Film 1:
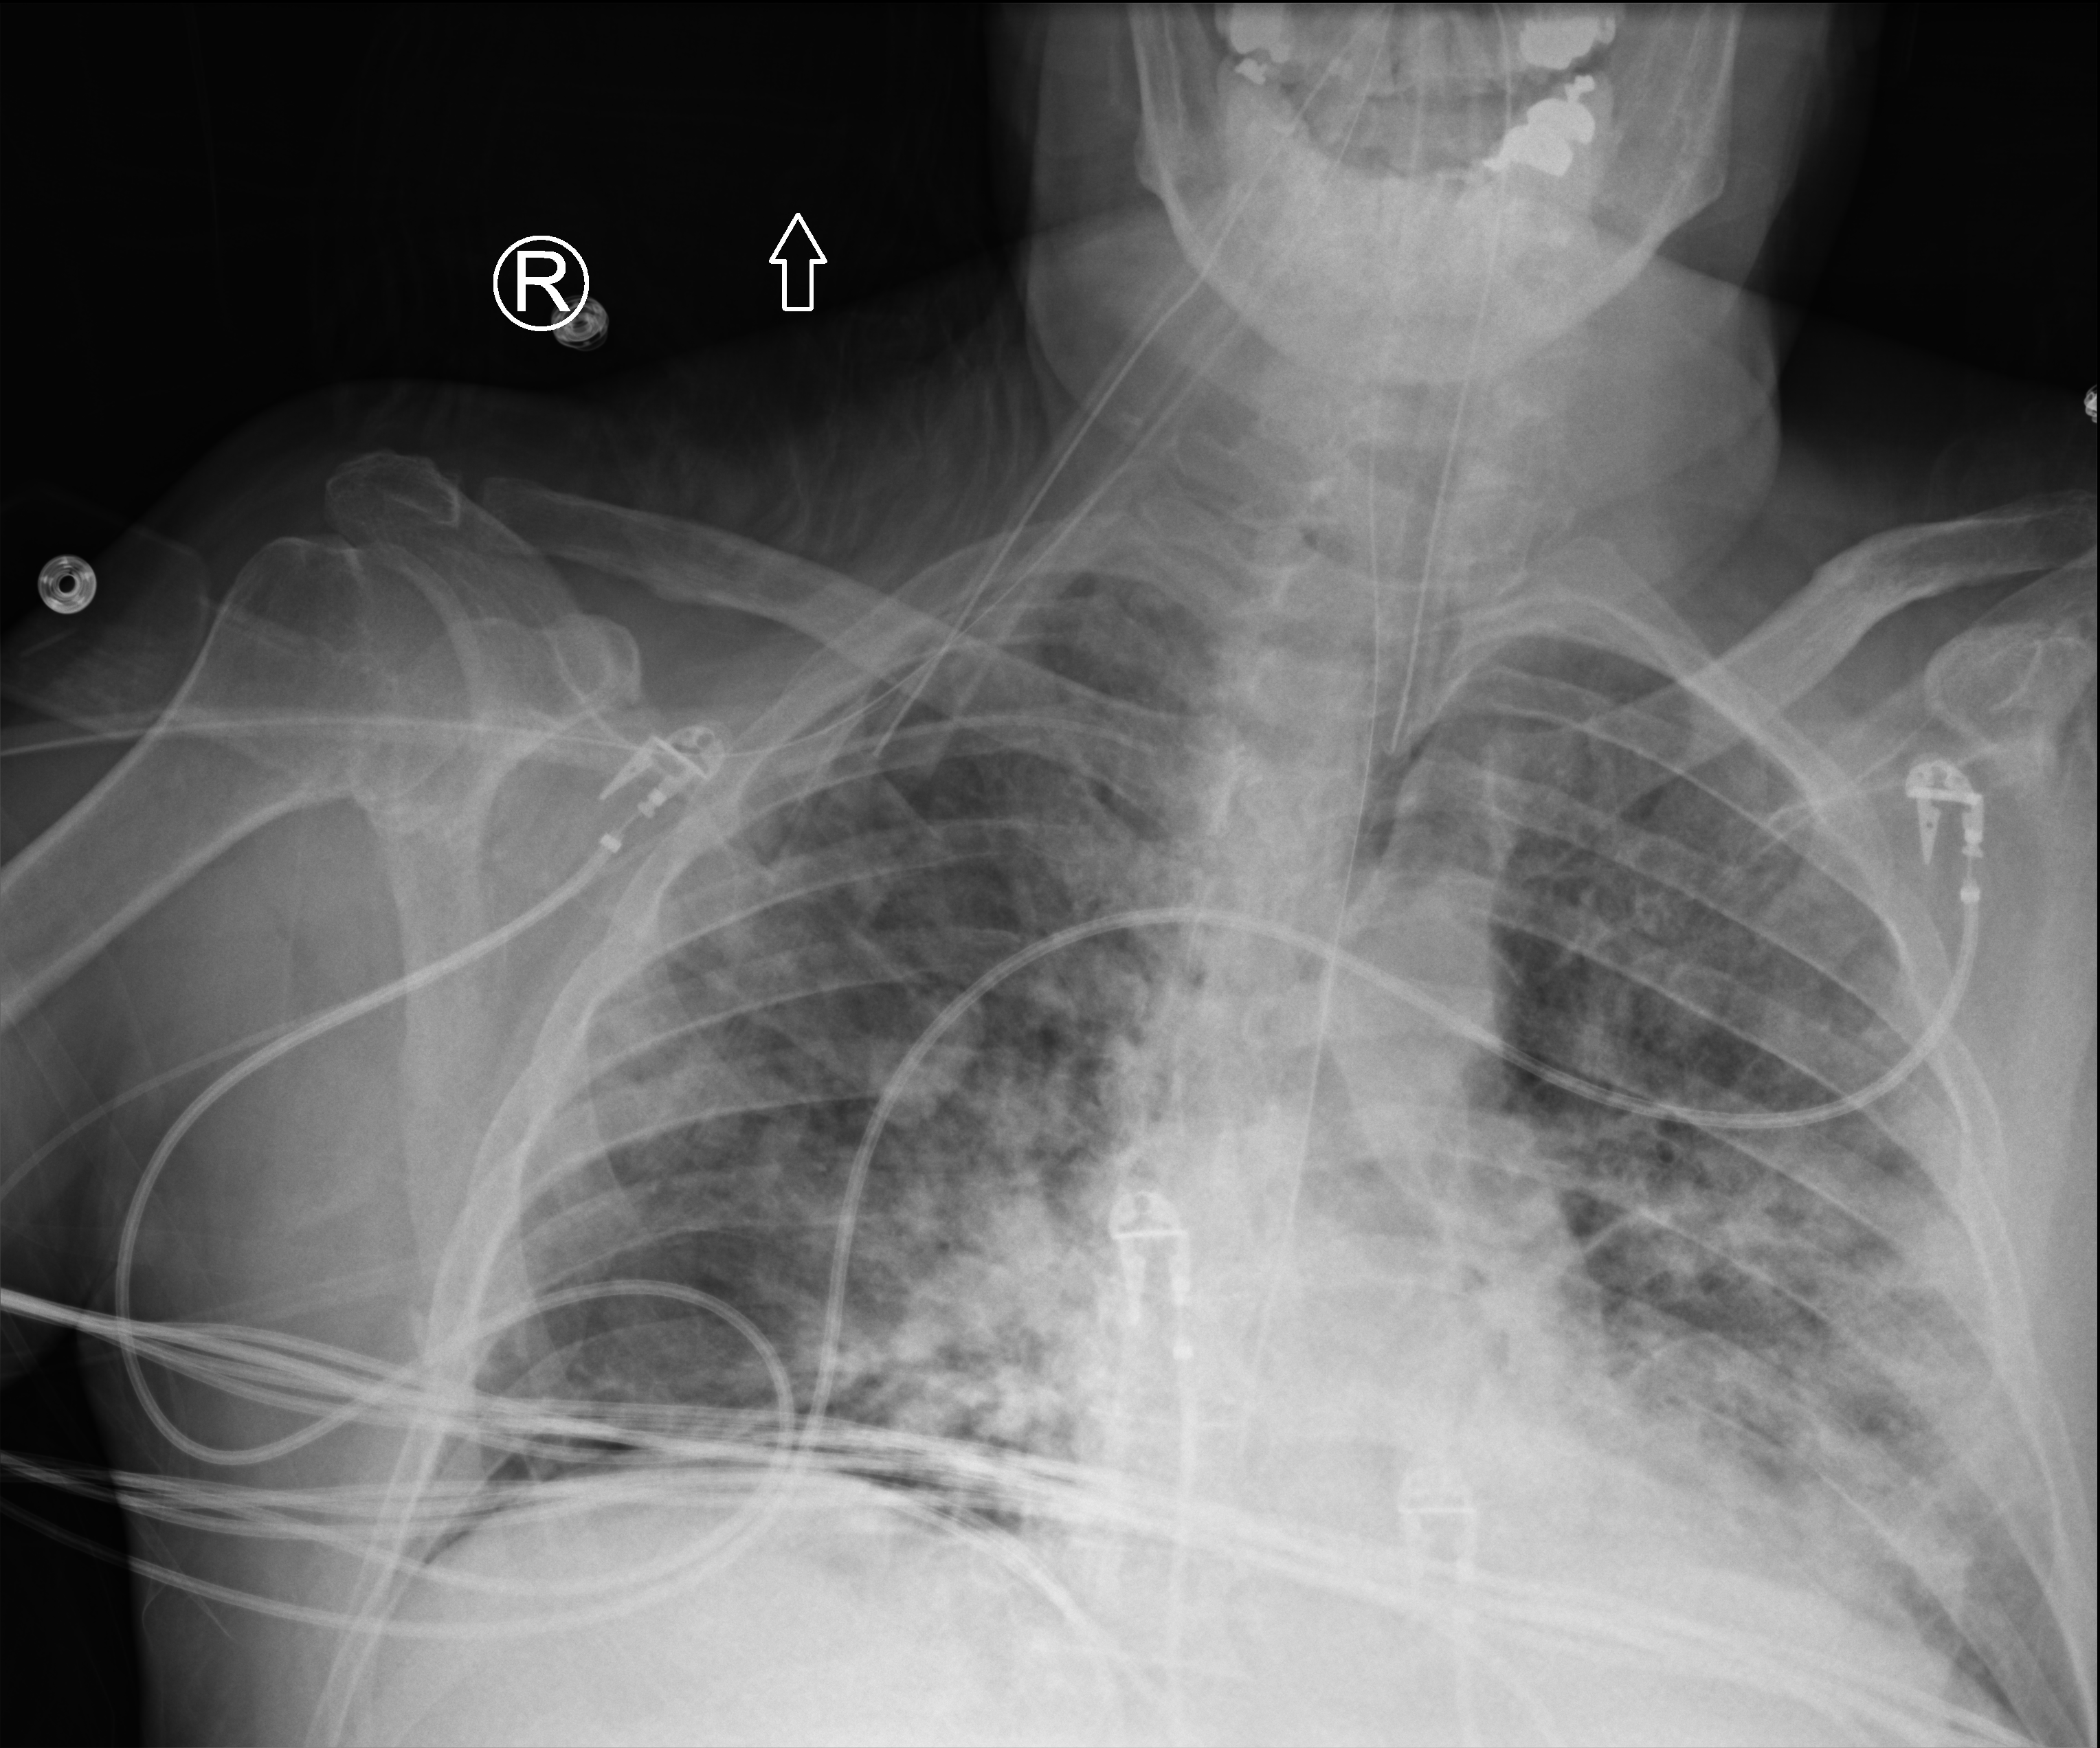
Frontal chest film.
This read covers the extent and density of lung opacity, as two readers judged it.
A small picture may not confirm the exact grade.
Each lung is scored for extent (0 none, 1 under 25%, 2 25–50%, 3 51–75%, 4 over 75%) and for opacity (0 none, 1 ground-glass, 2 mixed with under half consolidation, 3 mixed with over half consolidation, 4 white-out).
Reader 1: extent right 4, left 4 (total 8); opacity right 2, left 2 (total 4).
Reader 2: extent right 4, left 4 (total 8); opacity right 2, left 2 (total 4).
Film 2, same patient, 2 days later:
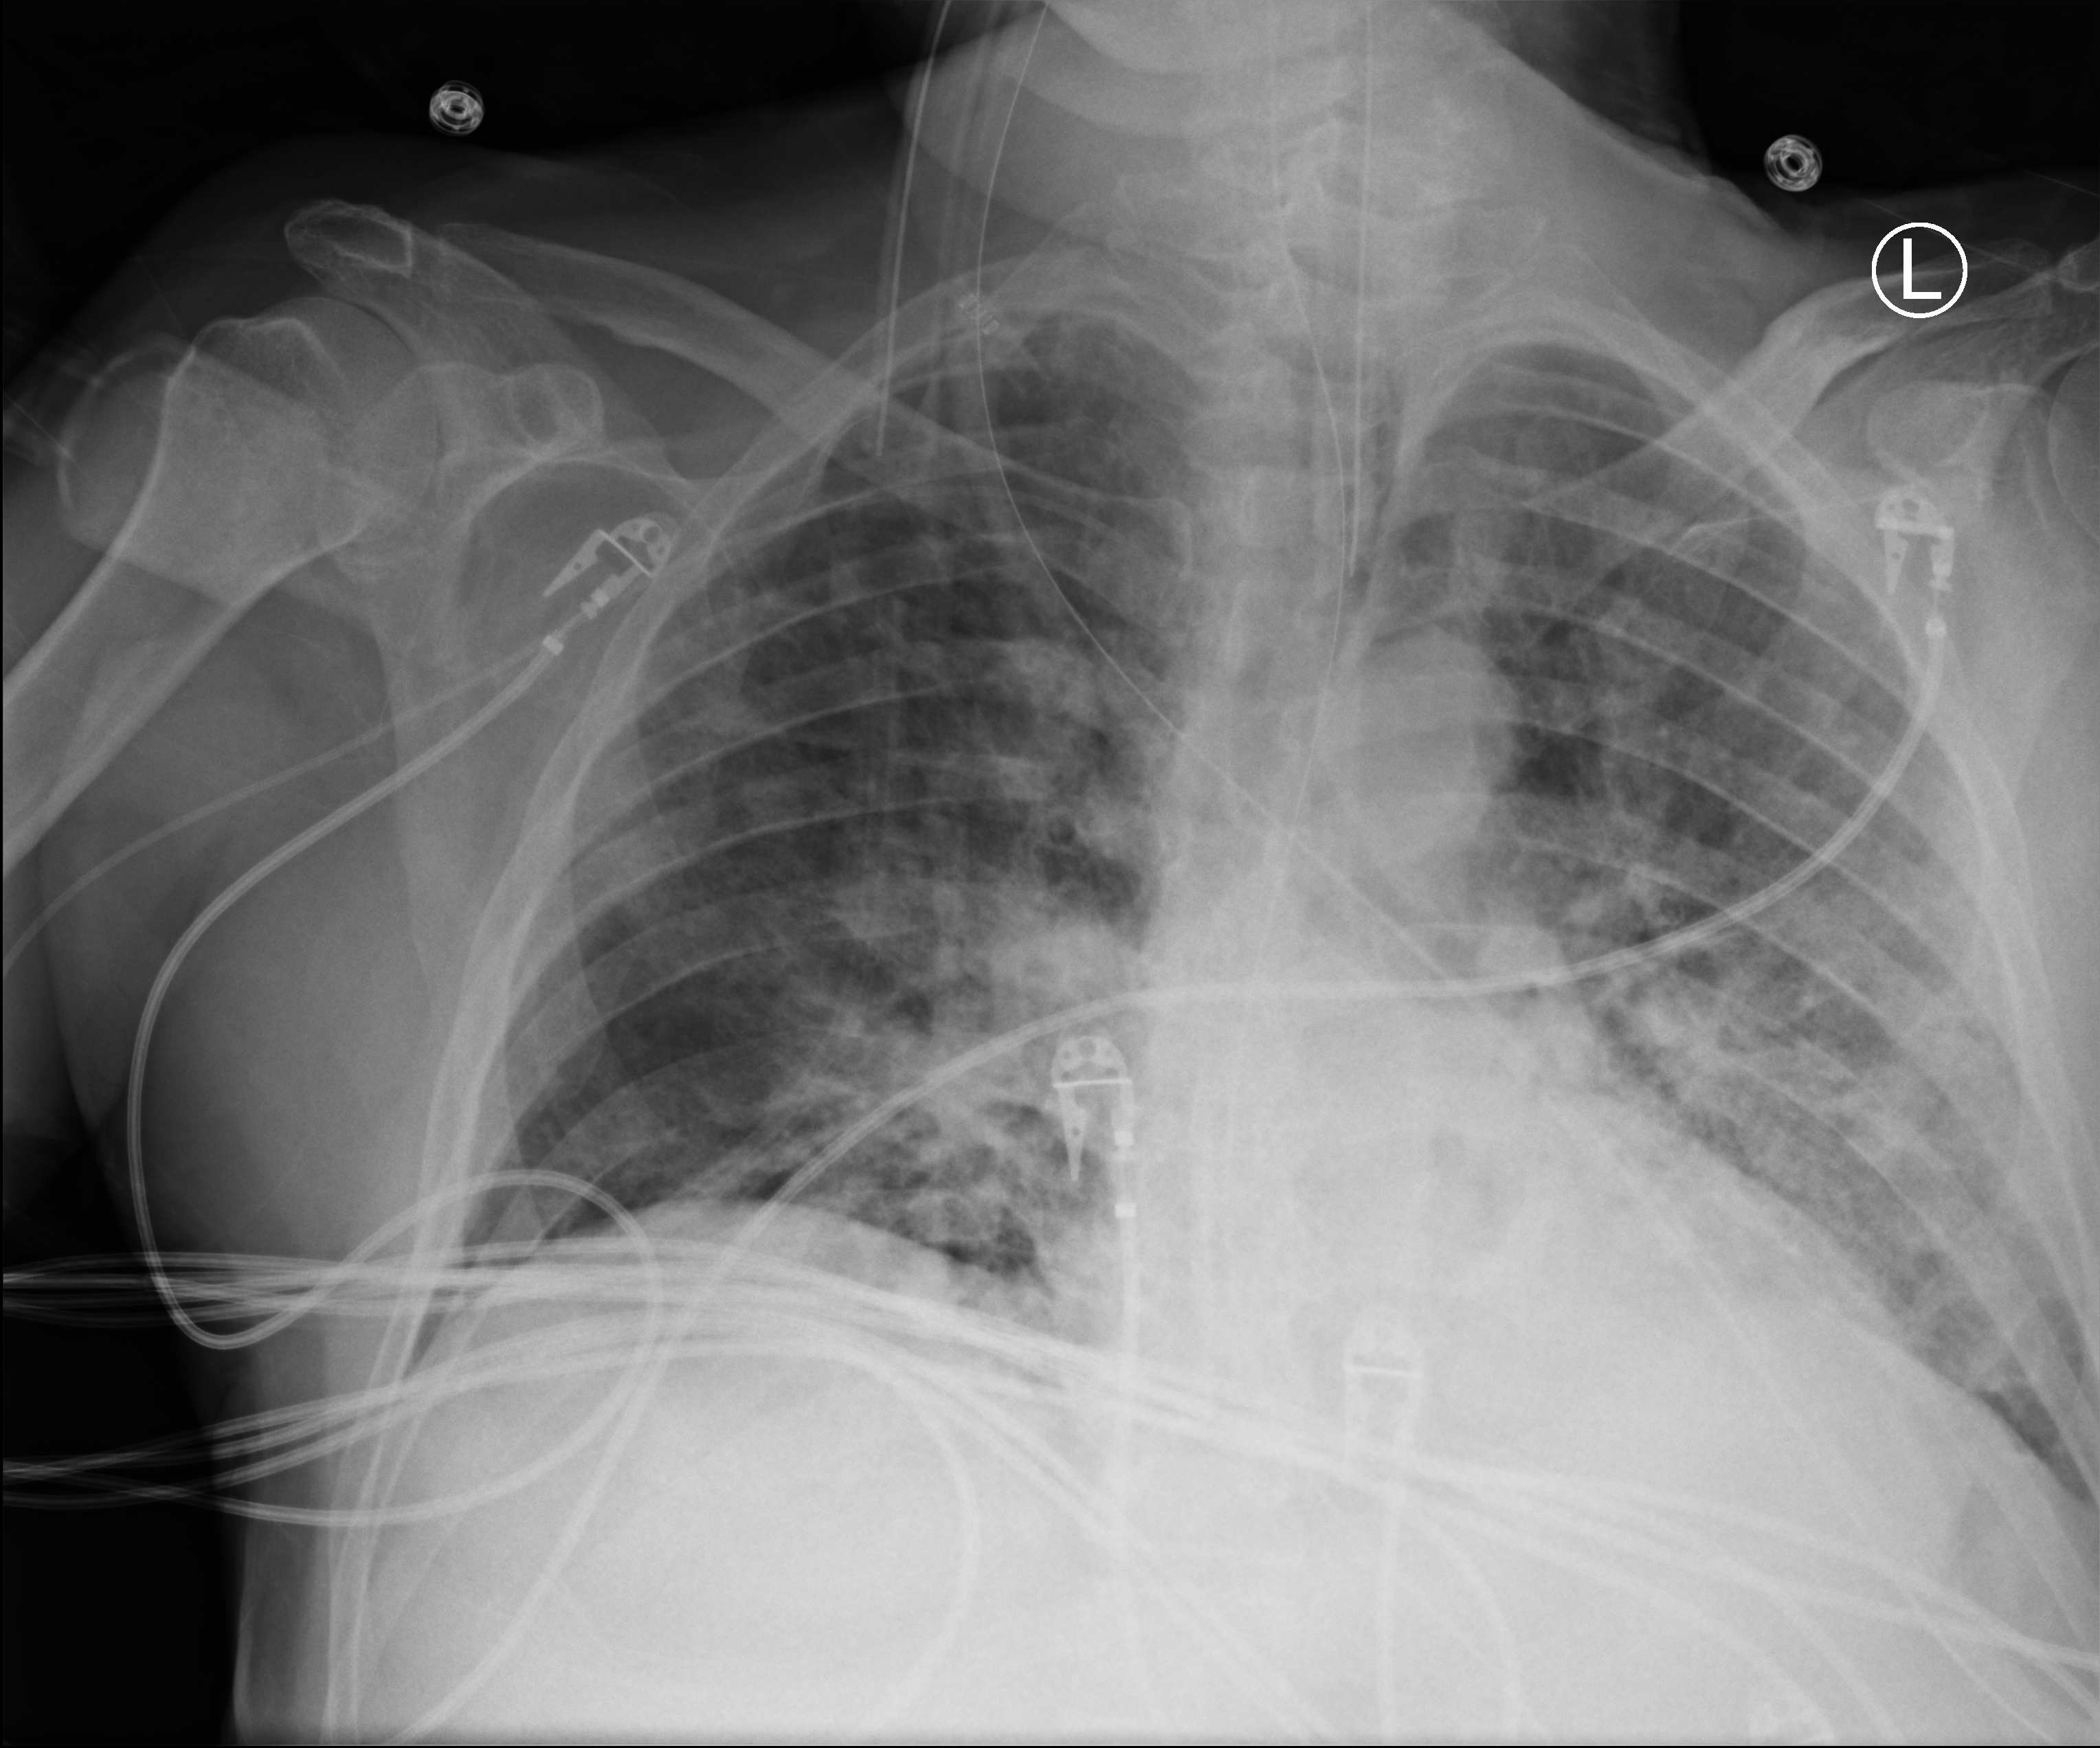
Reader 1: extent right 4, left 4 (total 8); opacity right 2, left 2 (total 4).
Reader 2: extent right 3, left 4 (total 7); opacity right 2, left 2 (total 4).
From the first film to the last, mean total extent fell from 8 to 7.5 of 8.